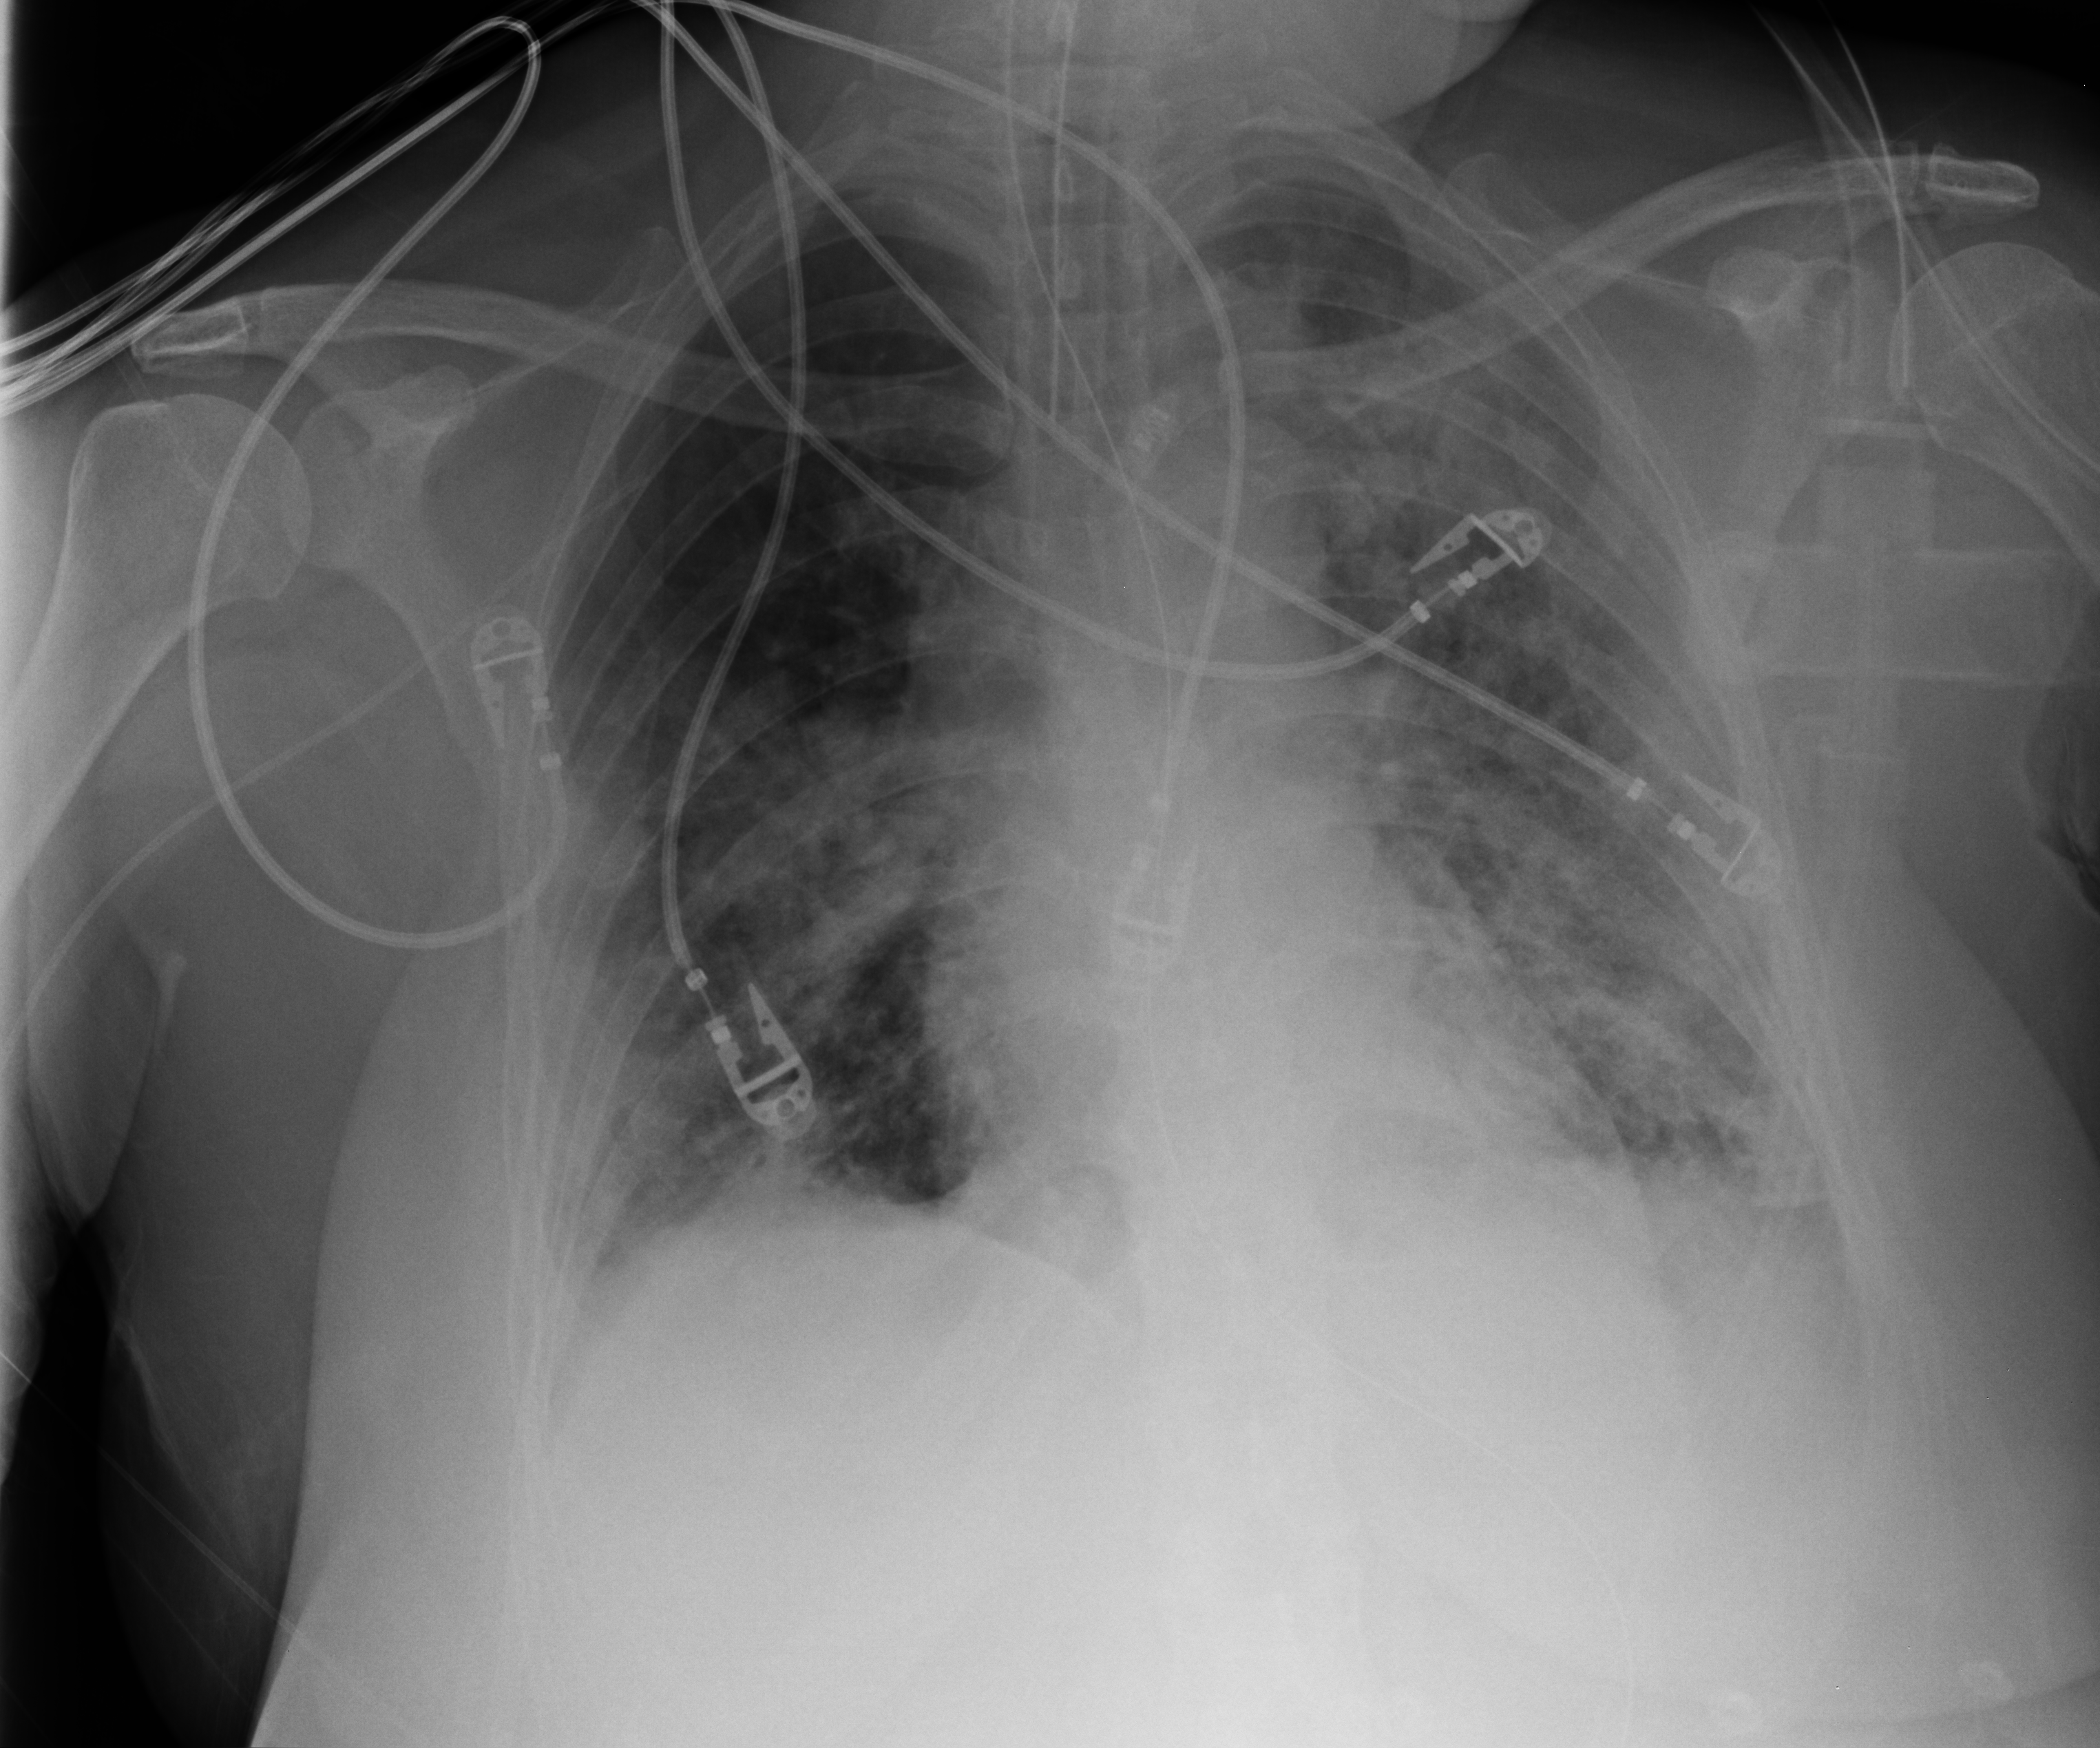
Frontal chest radiograph.
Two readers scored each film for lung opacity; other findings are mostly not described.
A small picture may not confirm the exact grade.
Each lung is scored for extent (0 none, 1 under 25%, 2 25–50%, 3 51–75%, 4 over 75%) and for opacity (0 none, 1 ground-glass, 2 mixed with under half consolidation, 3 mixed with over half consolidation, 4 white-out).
Reader 1: extent right 2, left 4 (total 6); opacity right 3, left 3 (total 6).
Reader 2: extent right 3, left 4 (total 7); opacity right 2, left 3 (total 5).